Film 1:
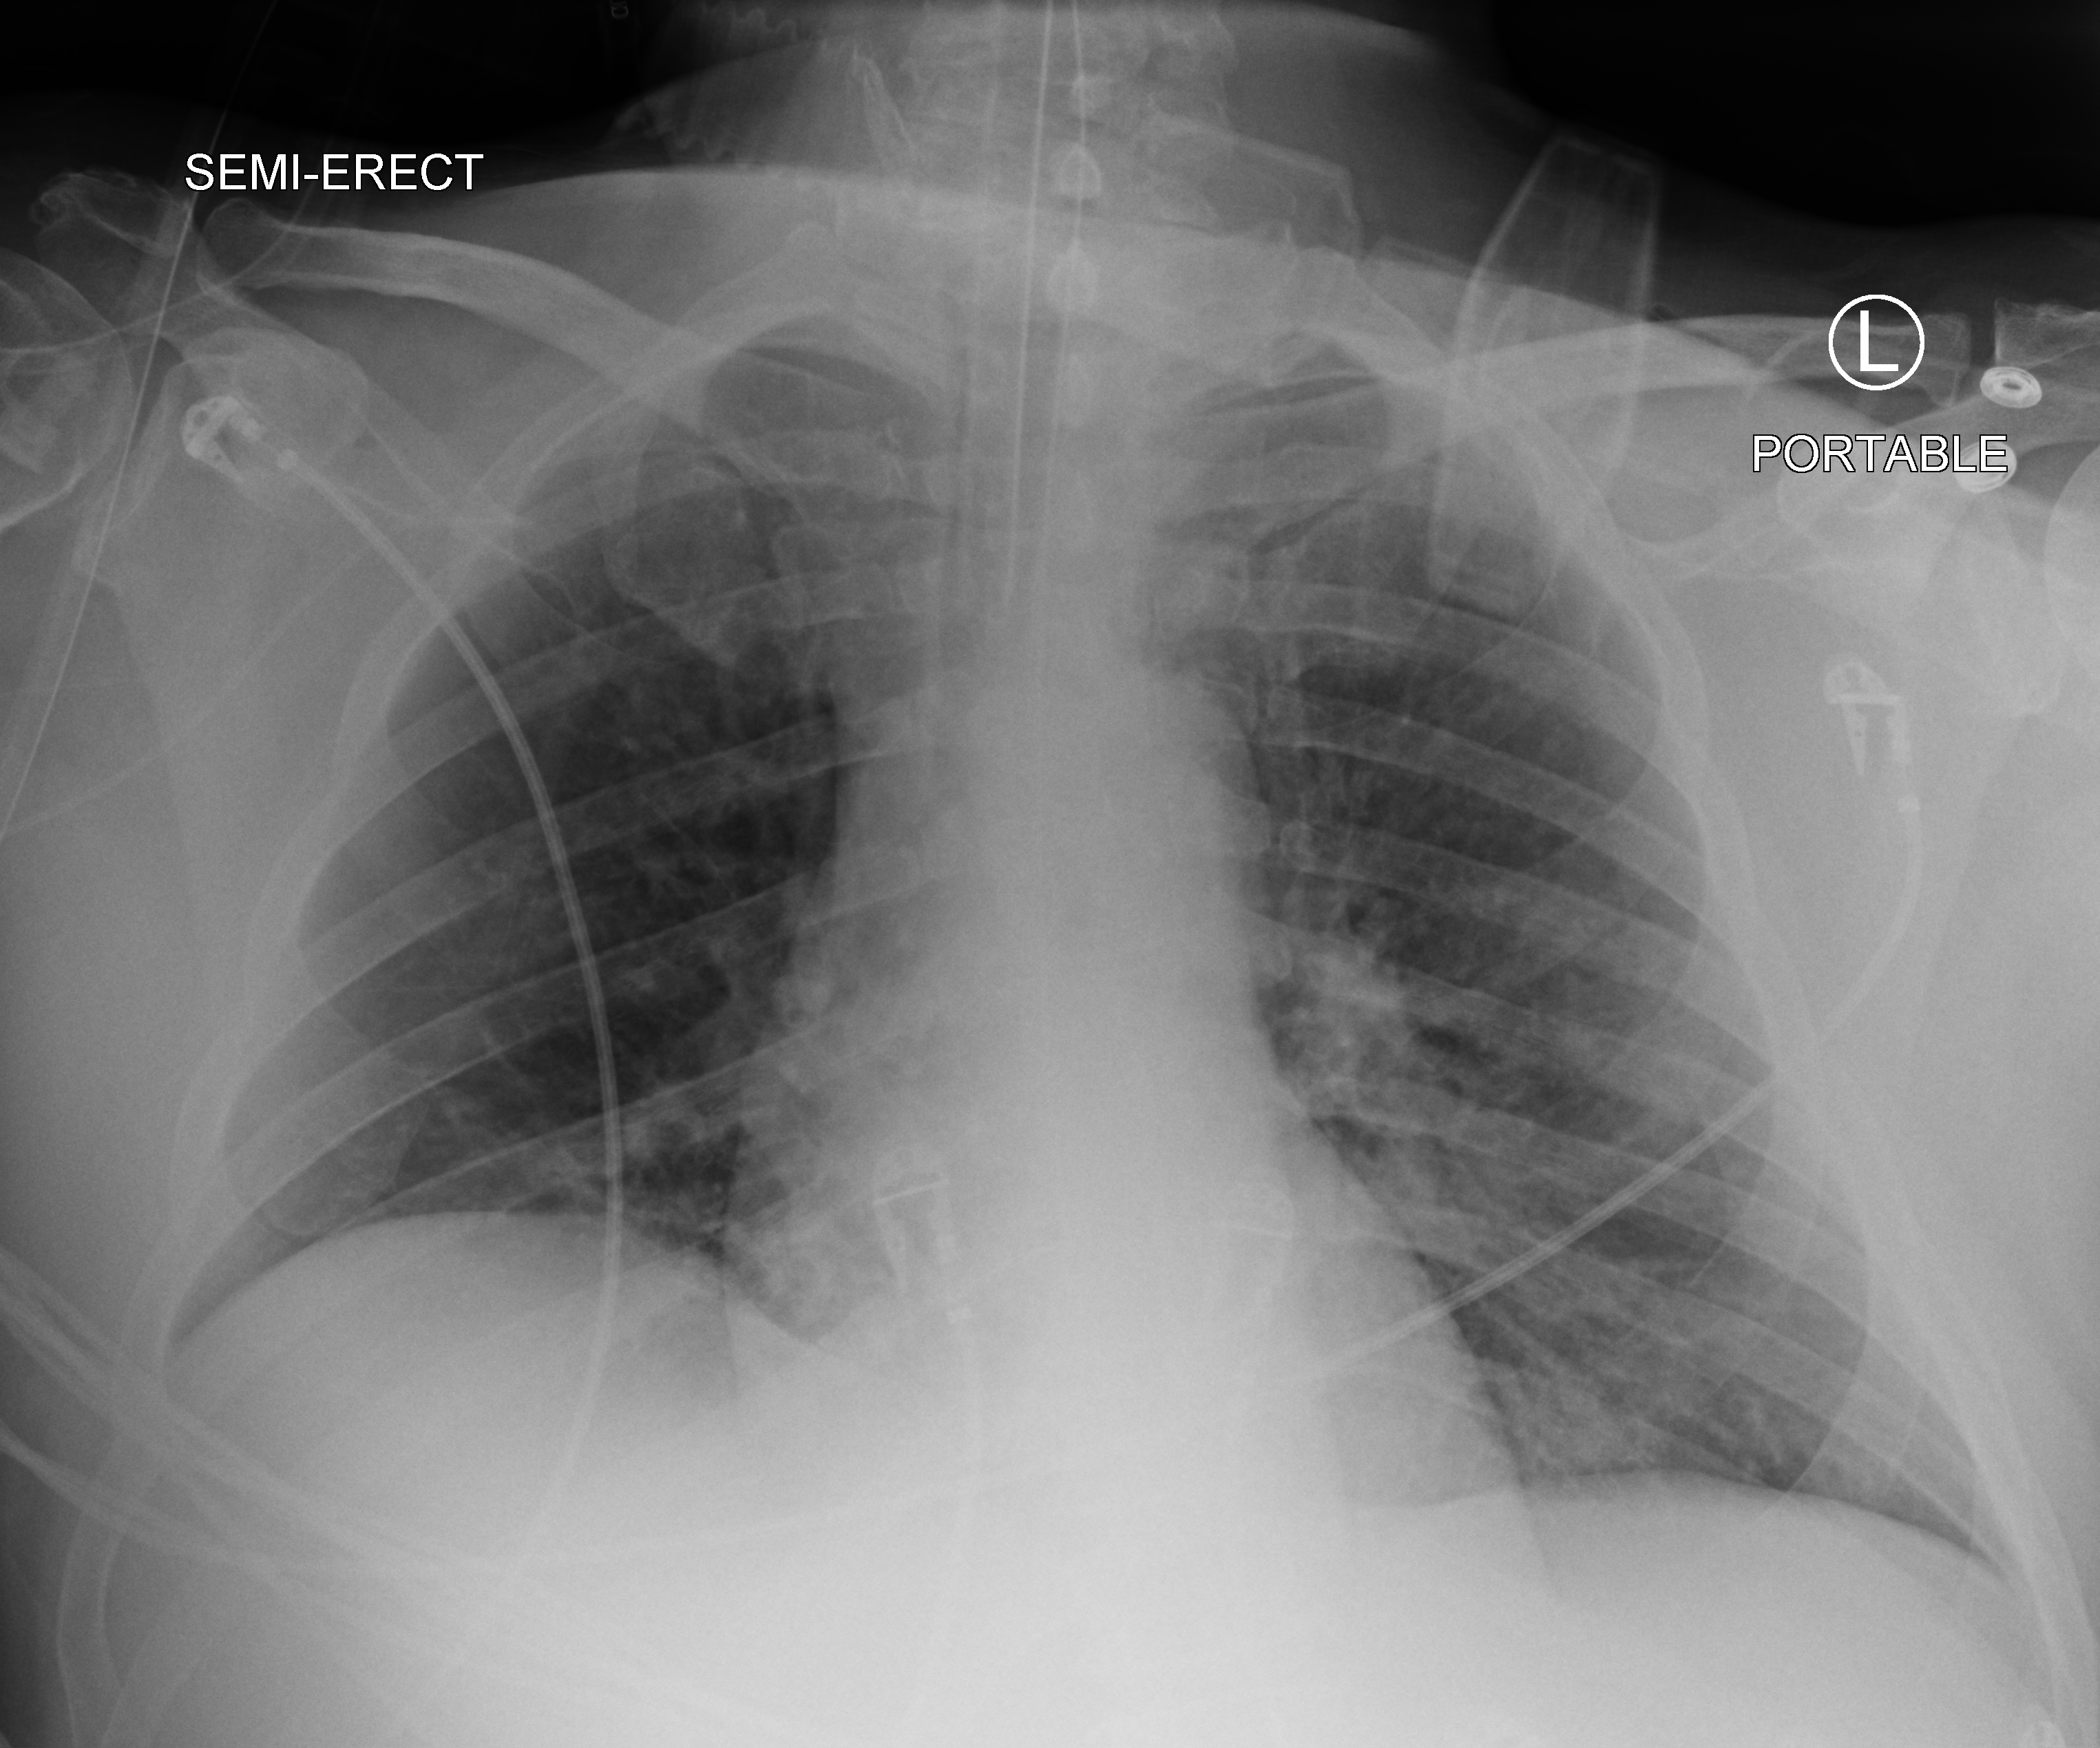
Frontal chest film.
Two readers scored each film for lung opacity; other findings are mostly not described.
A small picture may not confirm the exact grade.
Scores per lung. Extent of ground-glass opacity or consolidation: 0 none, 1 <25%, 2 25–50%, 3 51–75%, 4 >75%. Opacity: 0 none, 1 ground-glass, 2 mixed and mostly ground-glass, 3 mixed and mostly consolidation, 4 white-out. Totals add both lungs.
{"reads": [{"right_extent": 1, "right_opacity": 1, "left_extent": 2, "left_opacity": 1}, {"right_extent": 1, "right_opacity": 1, "left_extent": 2, "left_opacity": 1}]}
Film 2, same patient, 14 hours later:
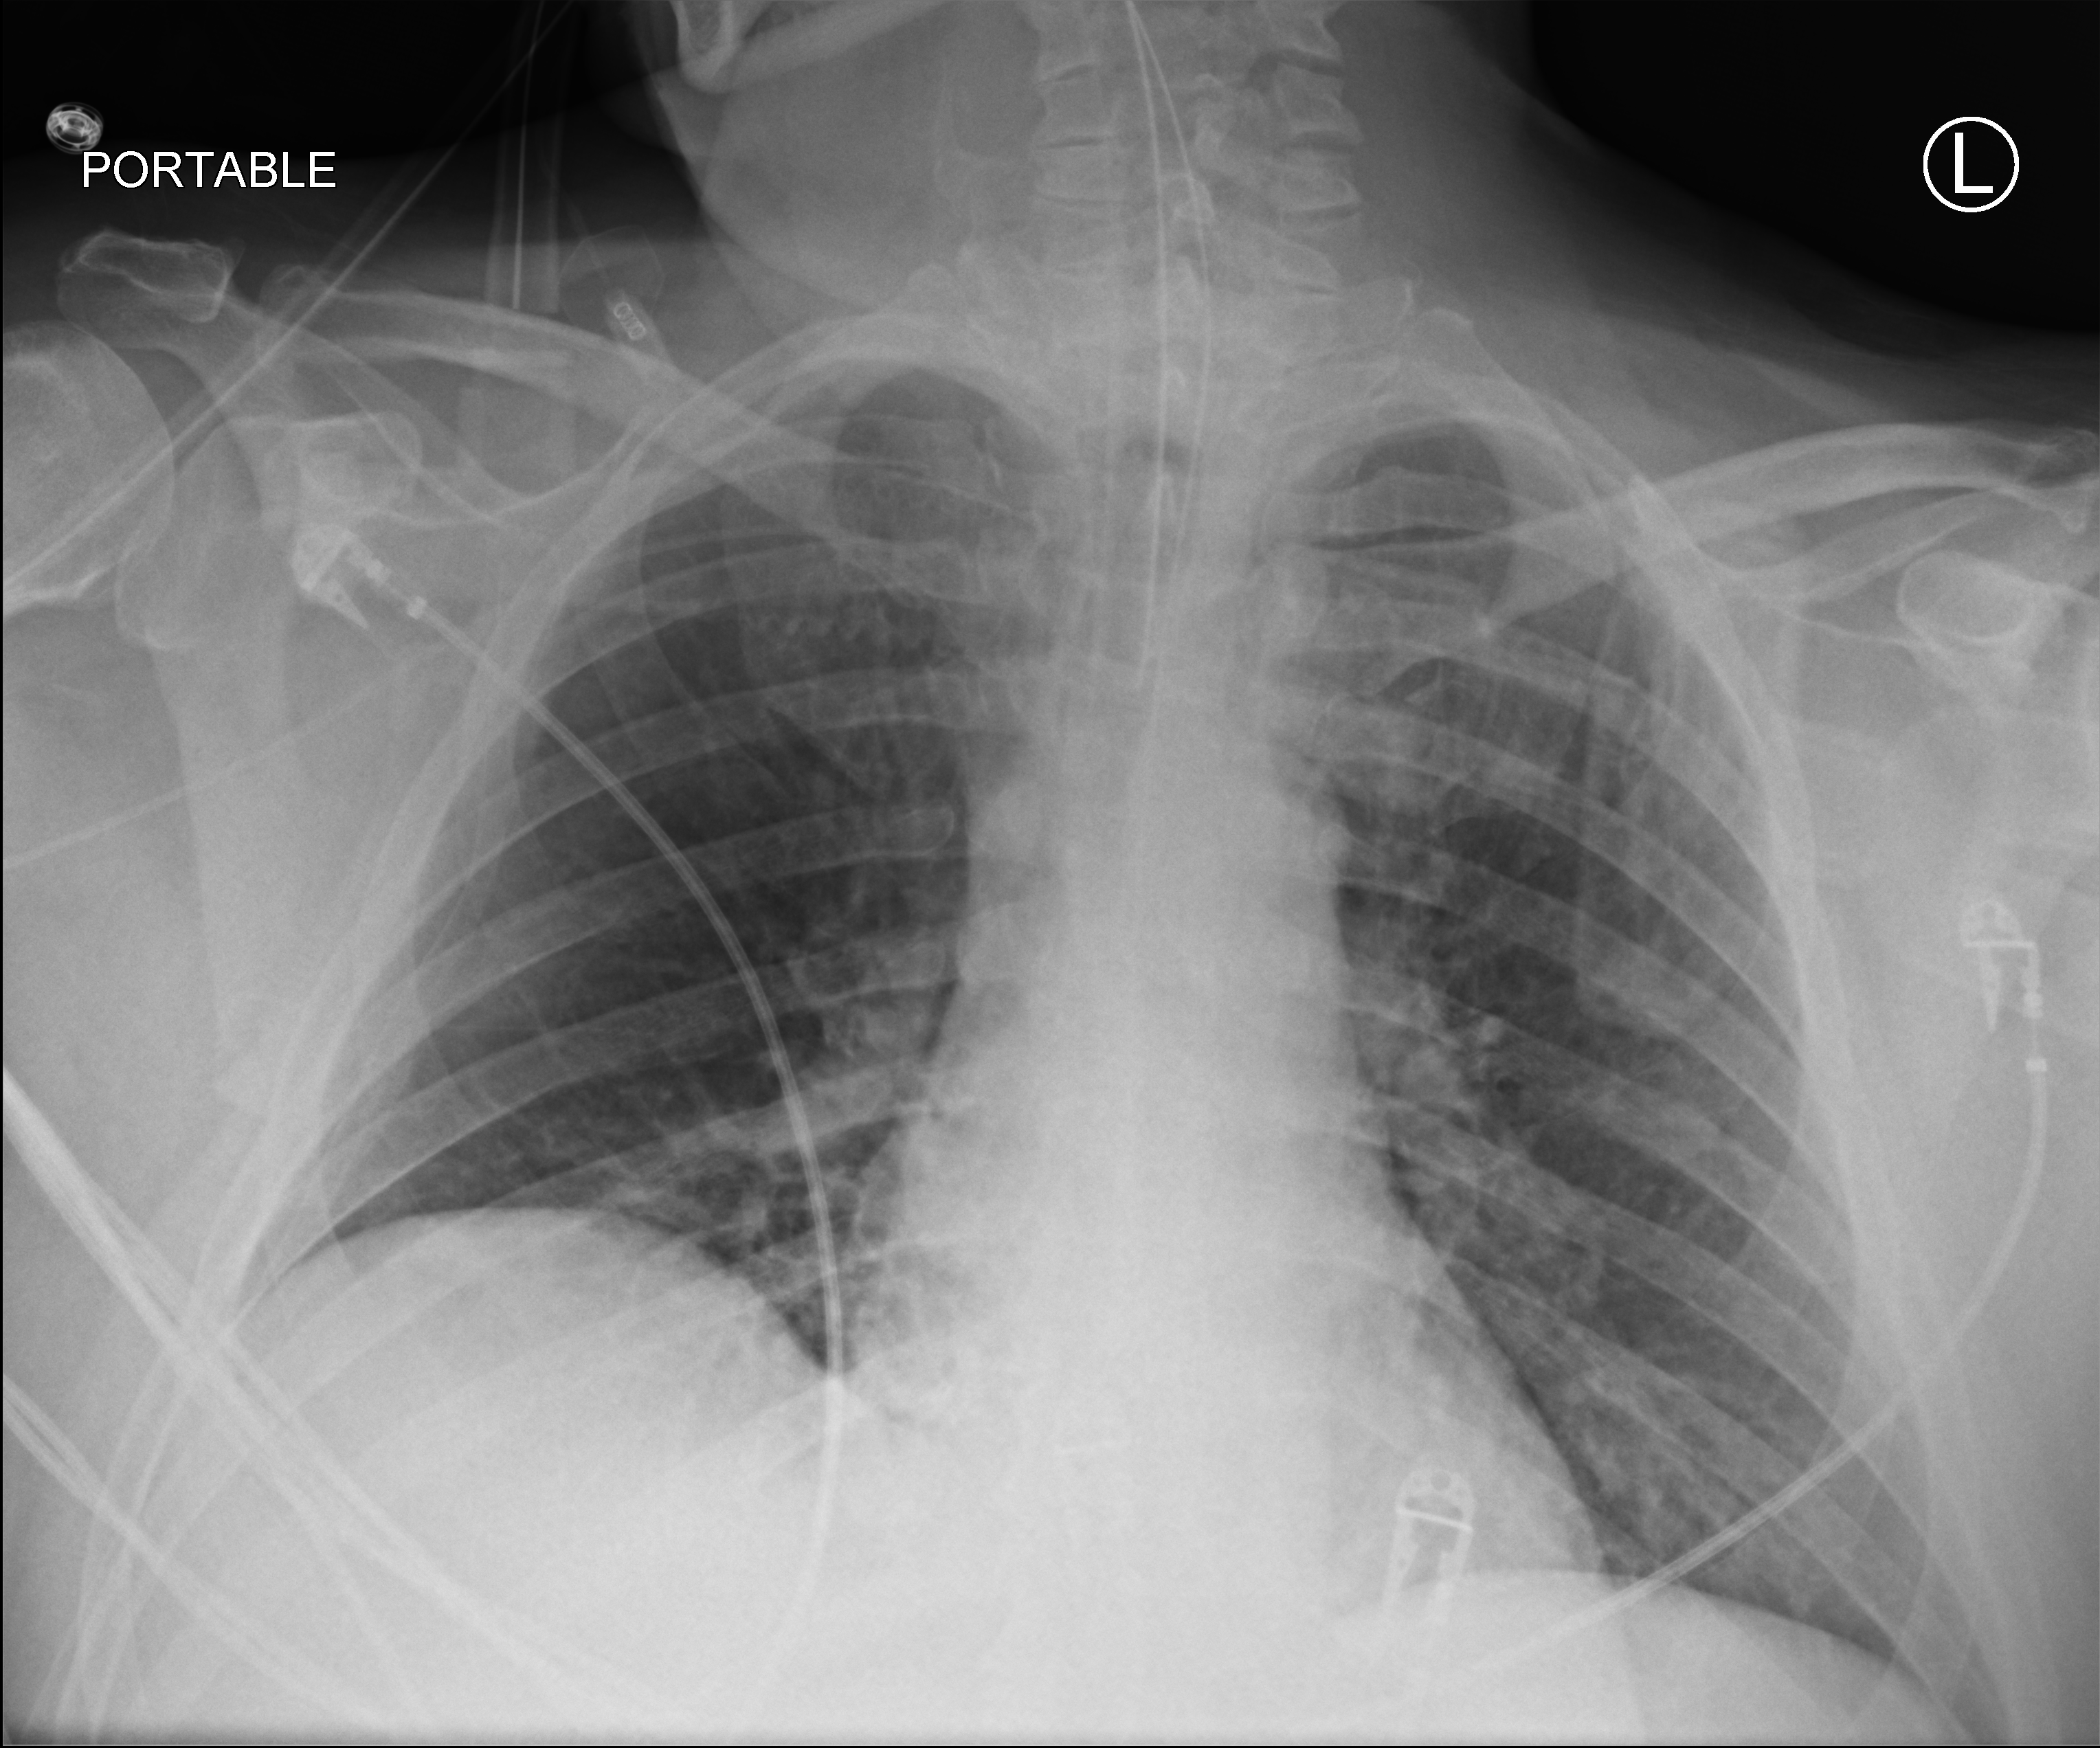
{"reads": [{"right_extent": 1, "right_opacity": 1, "left_extent": 1, "left_opacity": 1}, {"right_extent": 0, "right_opacity": 0, "left_extent": 1, "left_opacity": 1}]}
From the first film to the last, mean total extent fell from 3 to 1.5 of 8.